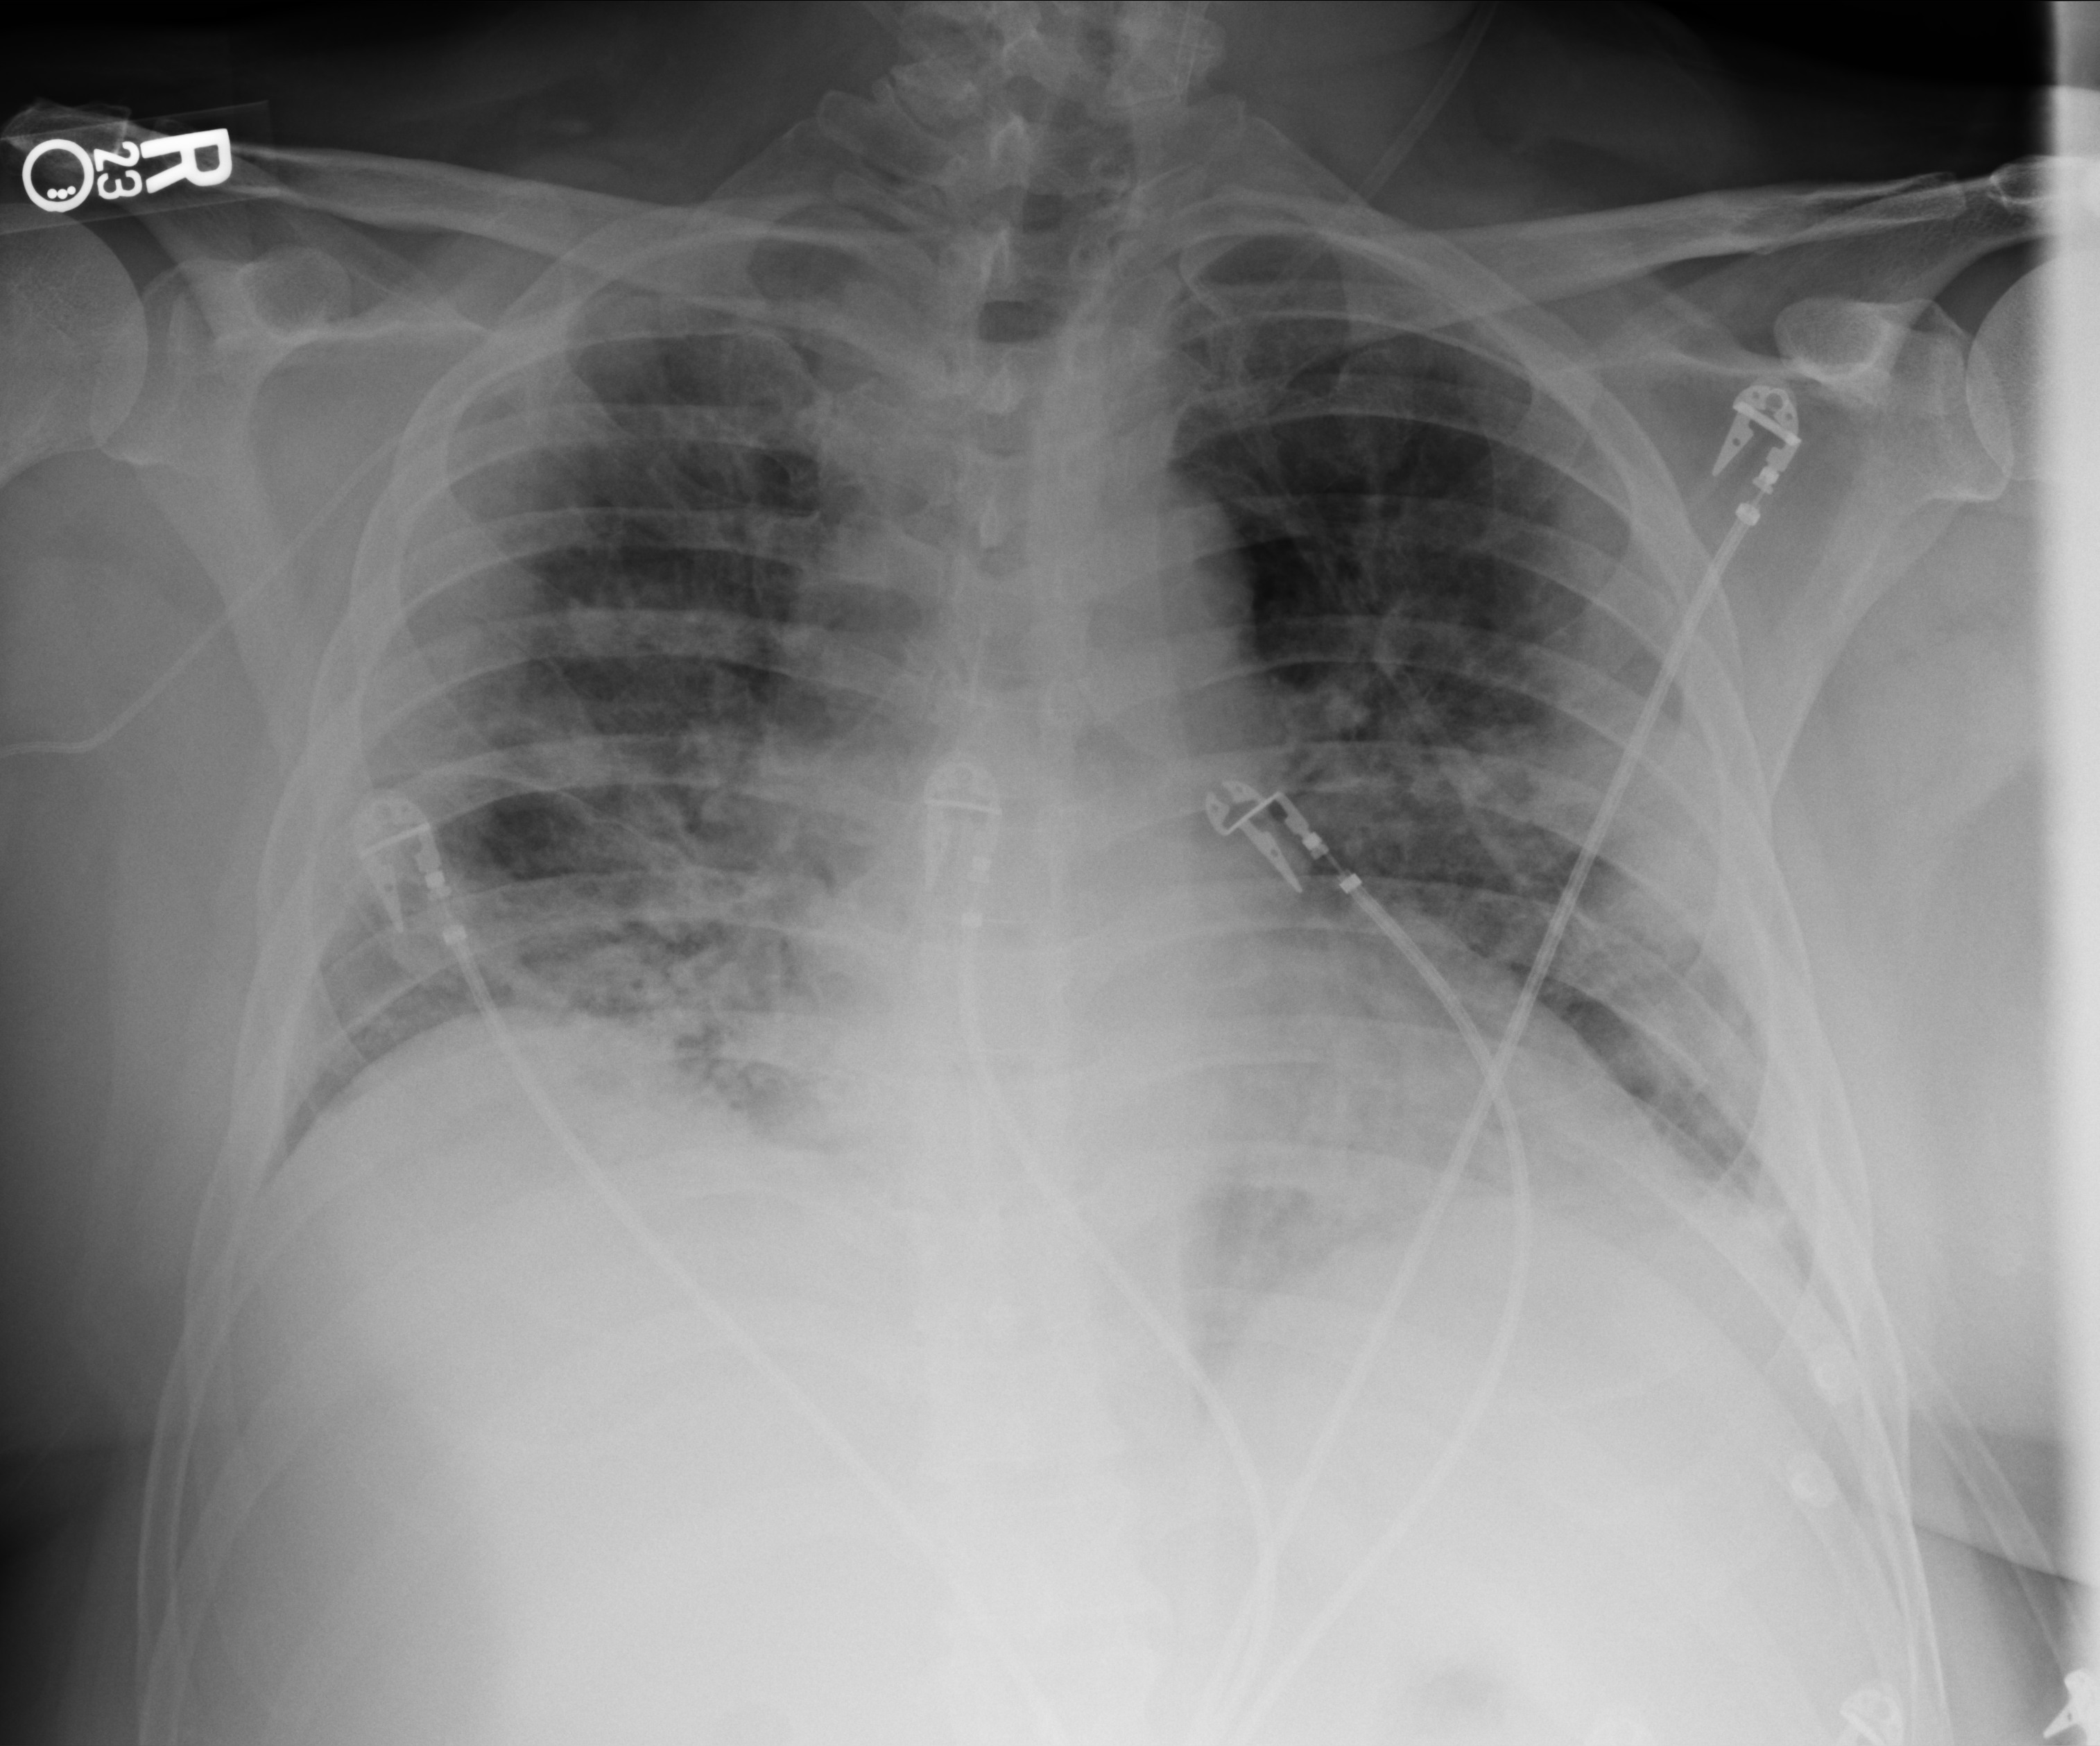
Frontal chest film.
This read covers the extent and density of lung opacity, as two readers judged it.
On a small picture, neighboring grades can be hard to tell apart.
Right lung: mixed opacity, mostly ground-glass, involving 51–100% (readers differ). Left lung: mixed opacity, mostly ground-glass, involving 51–75%.